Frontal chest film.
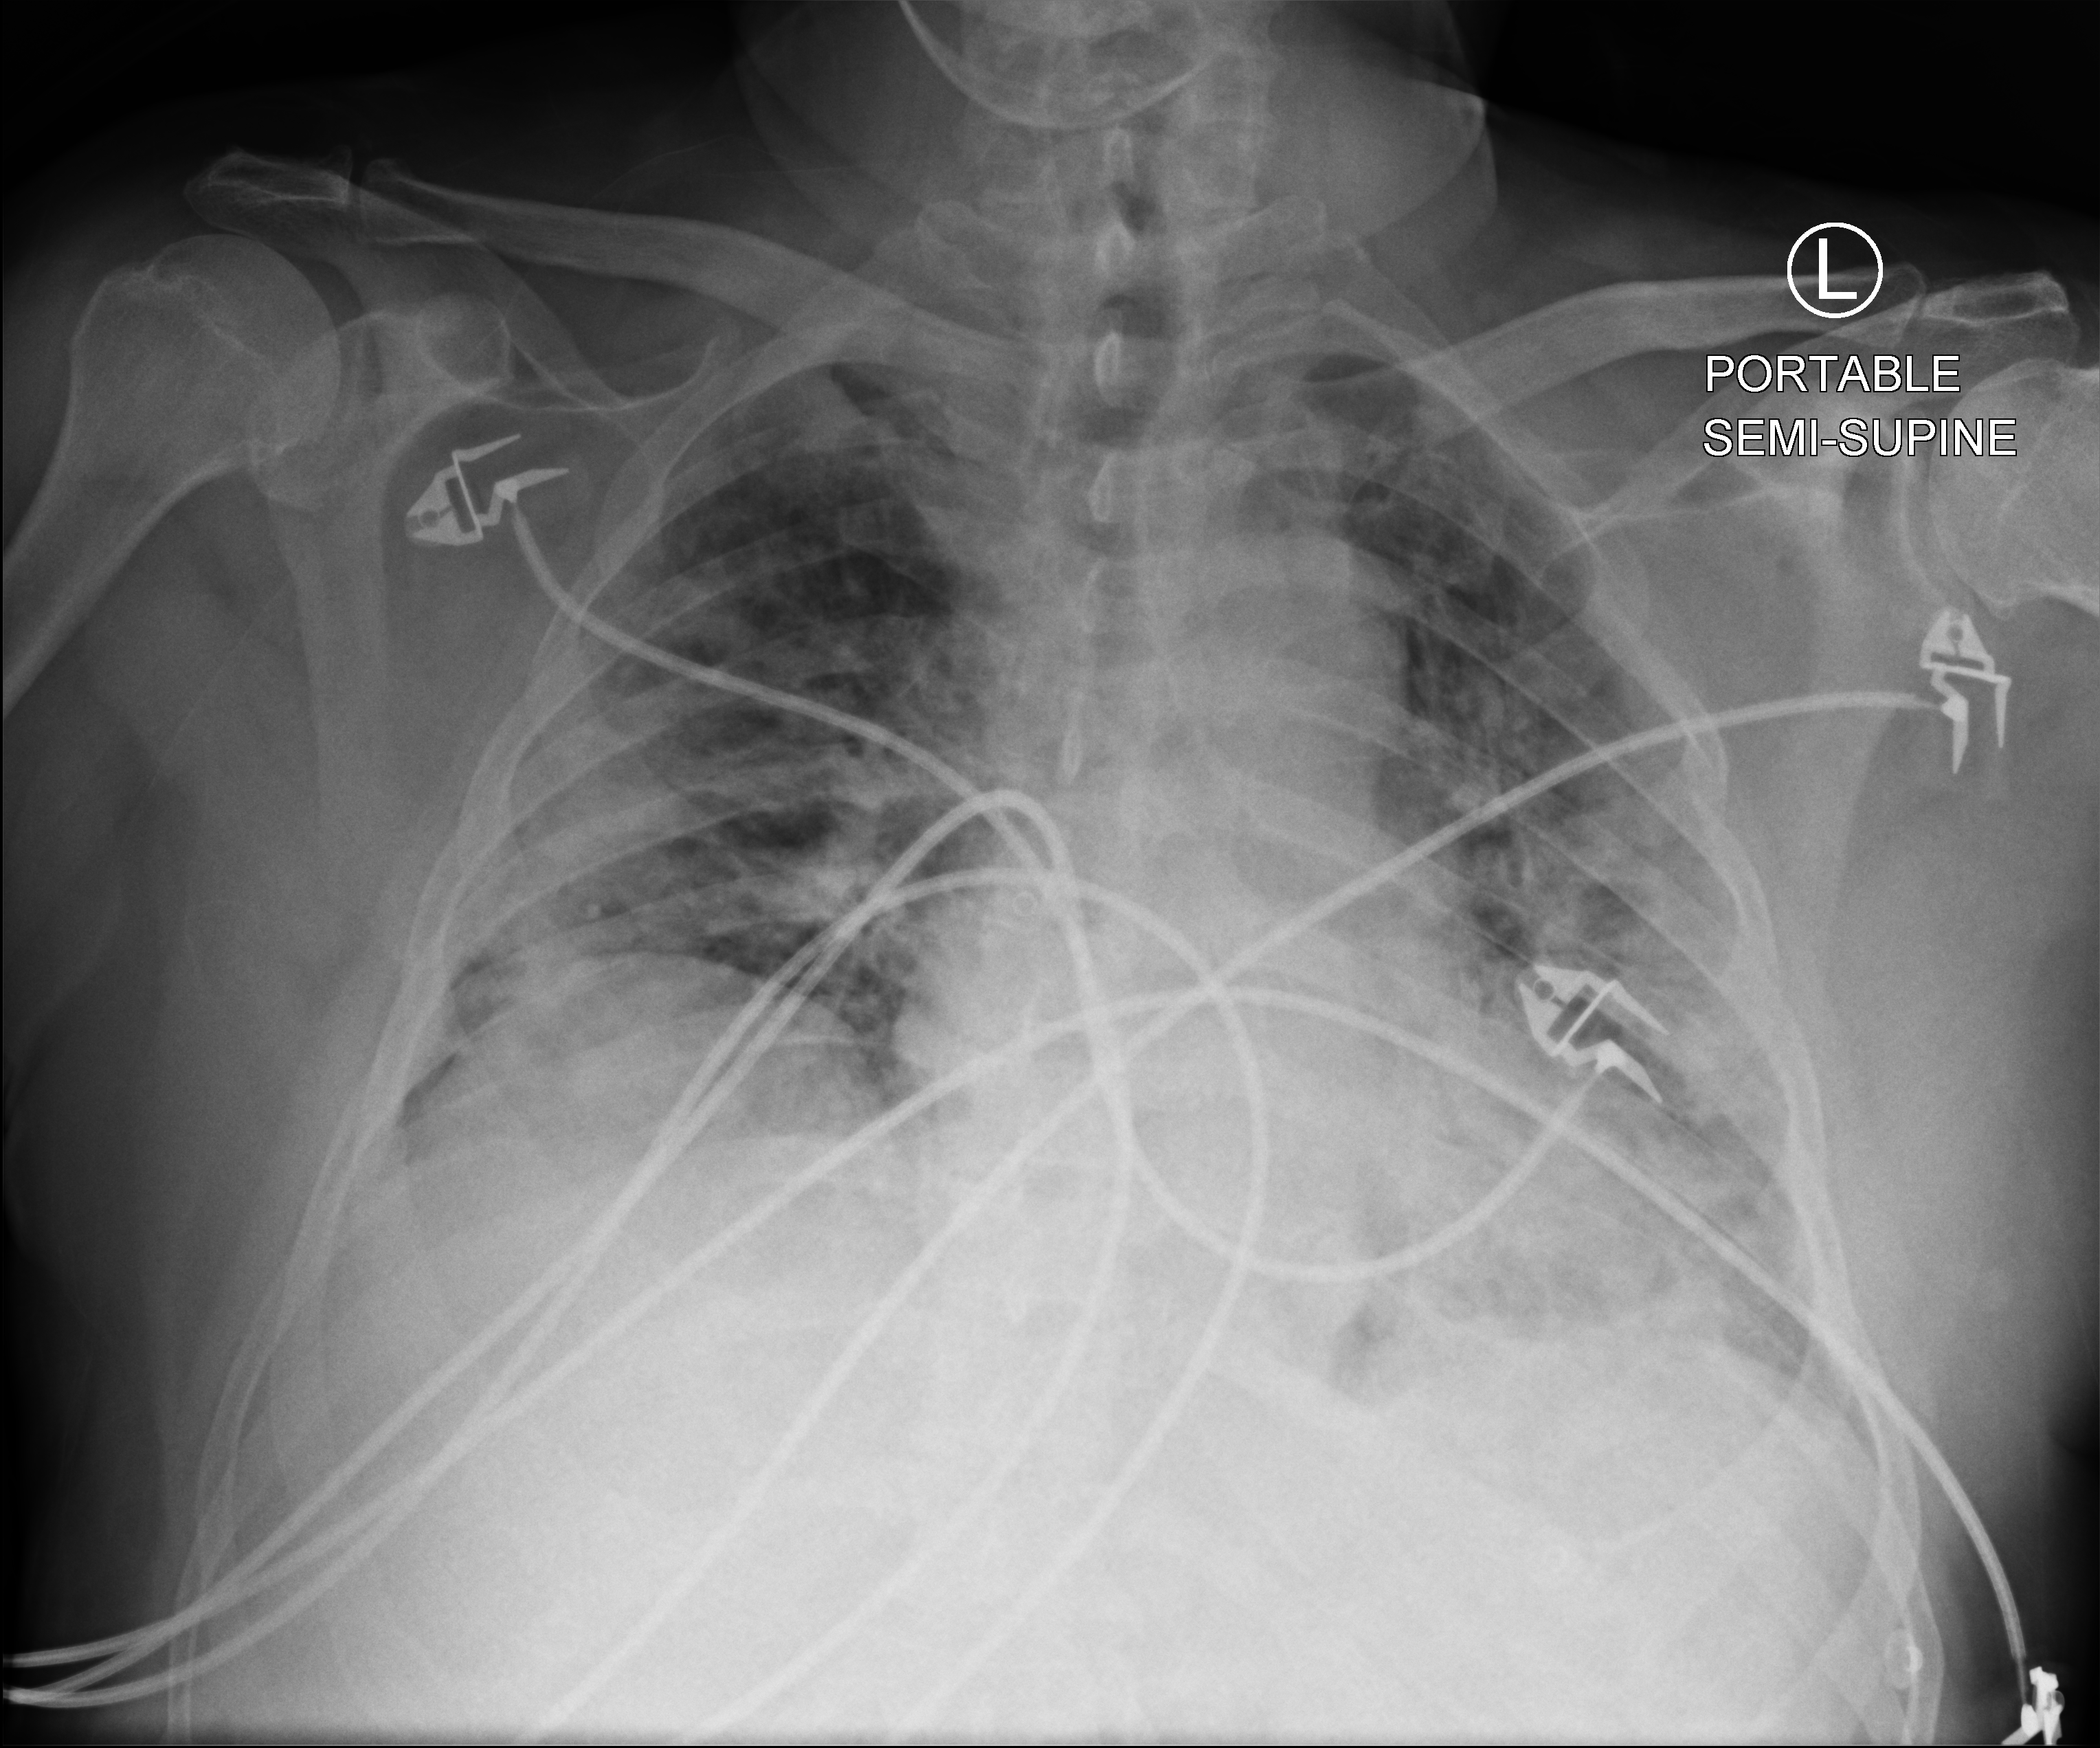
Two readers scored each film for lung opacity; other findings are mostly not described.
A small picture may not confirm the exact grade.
Right lung: one reader saw mixed opacity, mostly ground-glass, involving 25–50%; the other saw mixed opacity, mostly consolidation, involving 51–75%. Left lung: mixed opacity, mostly consolidation, involving 51–75%.